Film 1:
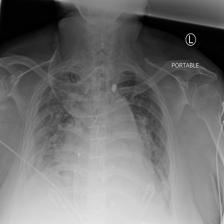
Frontal chest film.
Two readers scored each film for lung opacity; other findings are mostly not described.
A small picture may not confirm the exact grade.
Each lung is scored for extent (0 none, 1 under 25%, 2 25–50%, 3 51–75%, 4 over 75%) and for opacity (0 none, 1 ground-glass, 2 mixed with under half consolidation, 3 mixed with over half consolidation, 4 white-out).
{"reads": [{"right_extent": 4, "right_opacity": 1, "left_extent": 2, "left_opacity": 1}, {"right_extent": 3, "right_opacity": 2, "left_extent": 3, "left_opacity": 2}]}
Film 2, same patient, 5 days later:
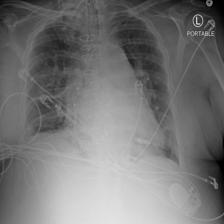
{"reads": [{"right_extent": 2, "right_opacity": 1, "left_extent": 1, "left_opacity": 1}, {"right_extent": 2, "right_opacity": 2, "left_extent": 2, "left_opacity": 2}]}
Mean total extent fell from 6 of 8 on the first film to 3.5 on the last.